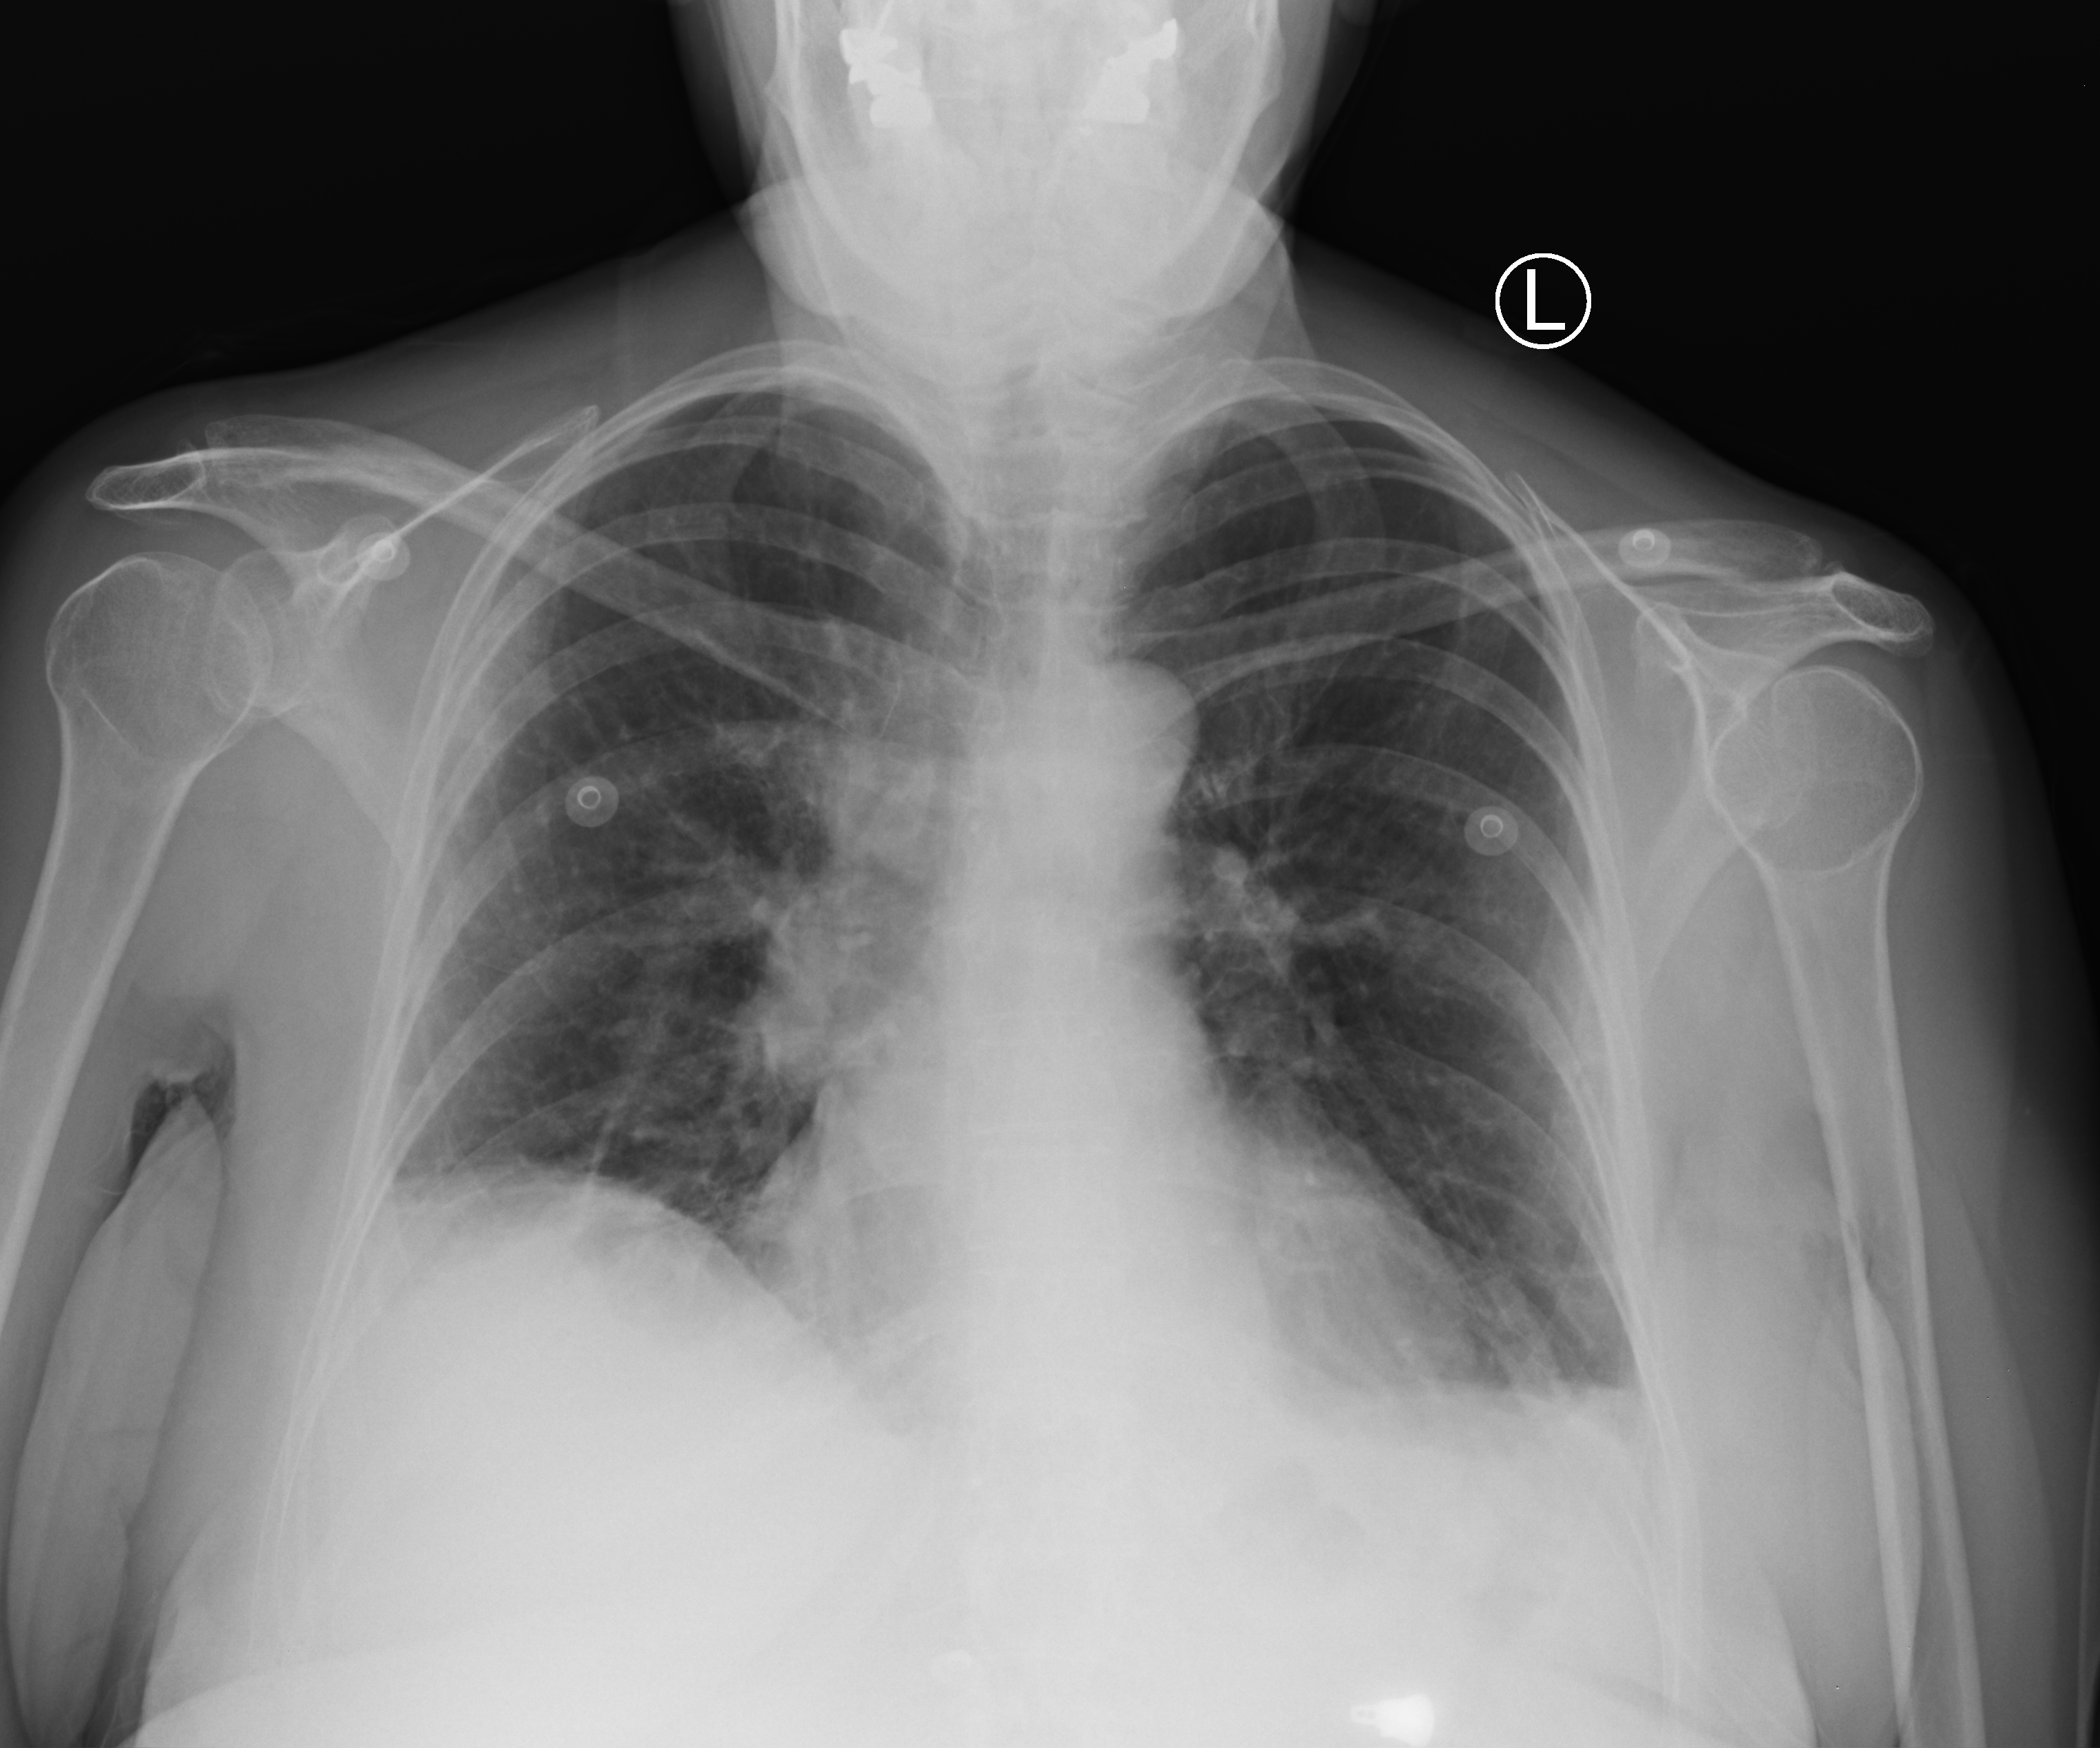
Frontal chest radiograph.
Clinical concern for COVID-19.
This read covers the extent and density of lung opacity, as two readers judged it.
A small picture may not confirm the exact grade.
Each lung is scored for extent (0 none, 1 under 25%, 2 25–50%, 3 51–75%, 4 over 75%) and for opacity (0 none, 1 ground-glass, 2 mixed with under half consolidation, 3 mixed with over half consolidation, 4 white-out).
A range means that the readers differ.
Right lung extent 0, opacity 0; left lung extent 0, opacity 0. Mean totals: extent 0 of 8, opacity 0 of 8.